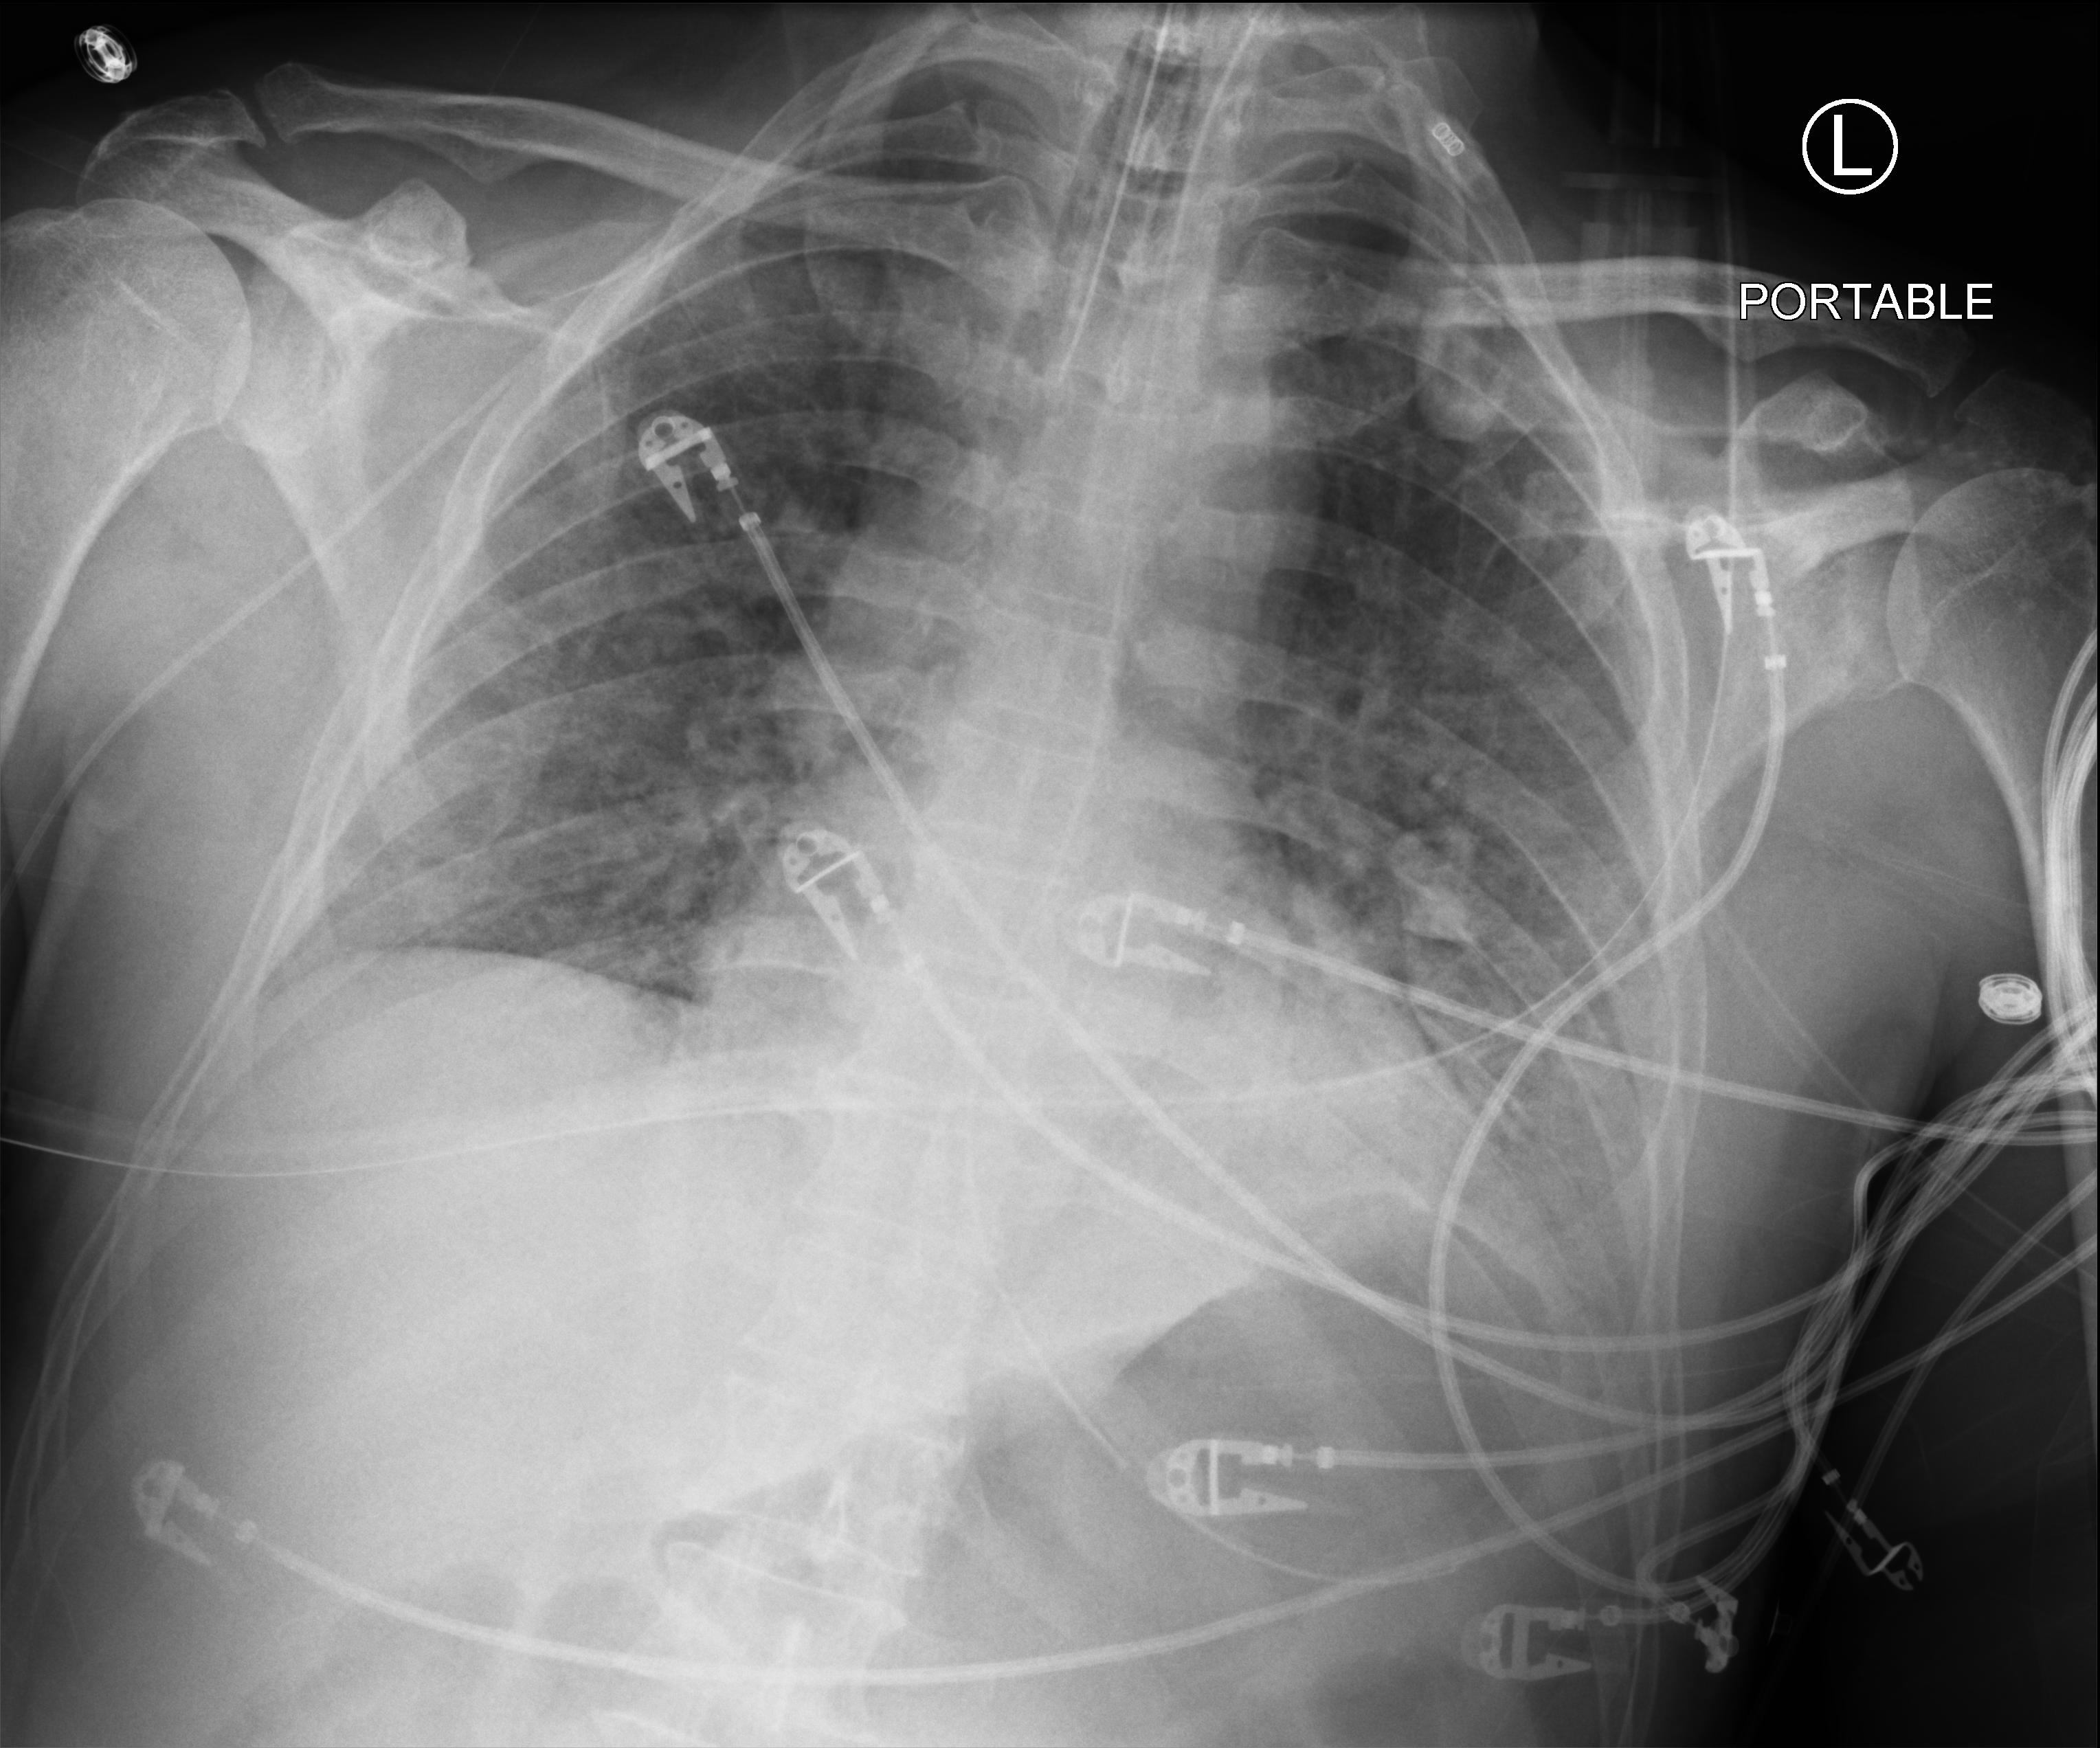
Frontal chest film.
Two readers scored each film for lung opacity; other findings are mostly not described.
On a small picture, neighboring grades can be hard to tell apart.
Right lung: one reader saw ground-glass opacity, involving 25–50%; the other saw mixed opacity, mostly ground-glass, involving 25–50%. Left lung: mixed opacity, mostly ground-glass, involving 25–50%.